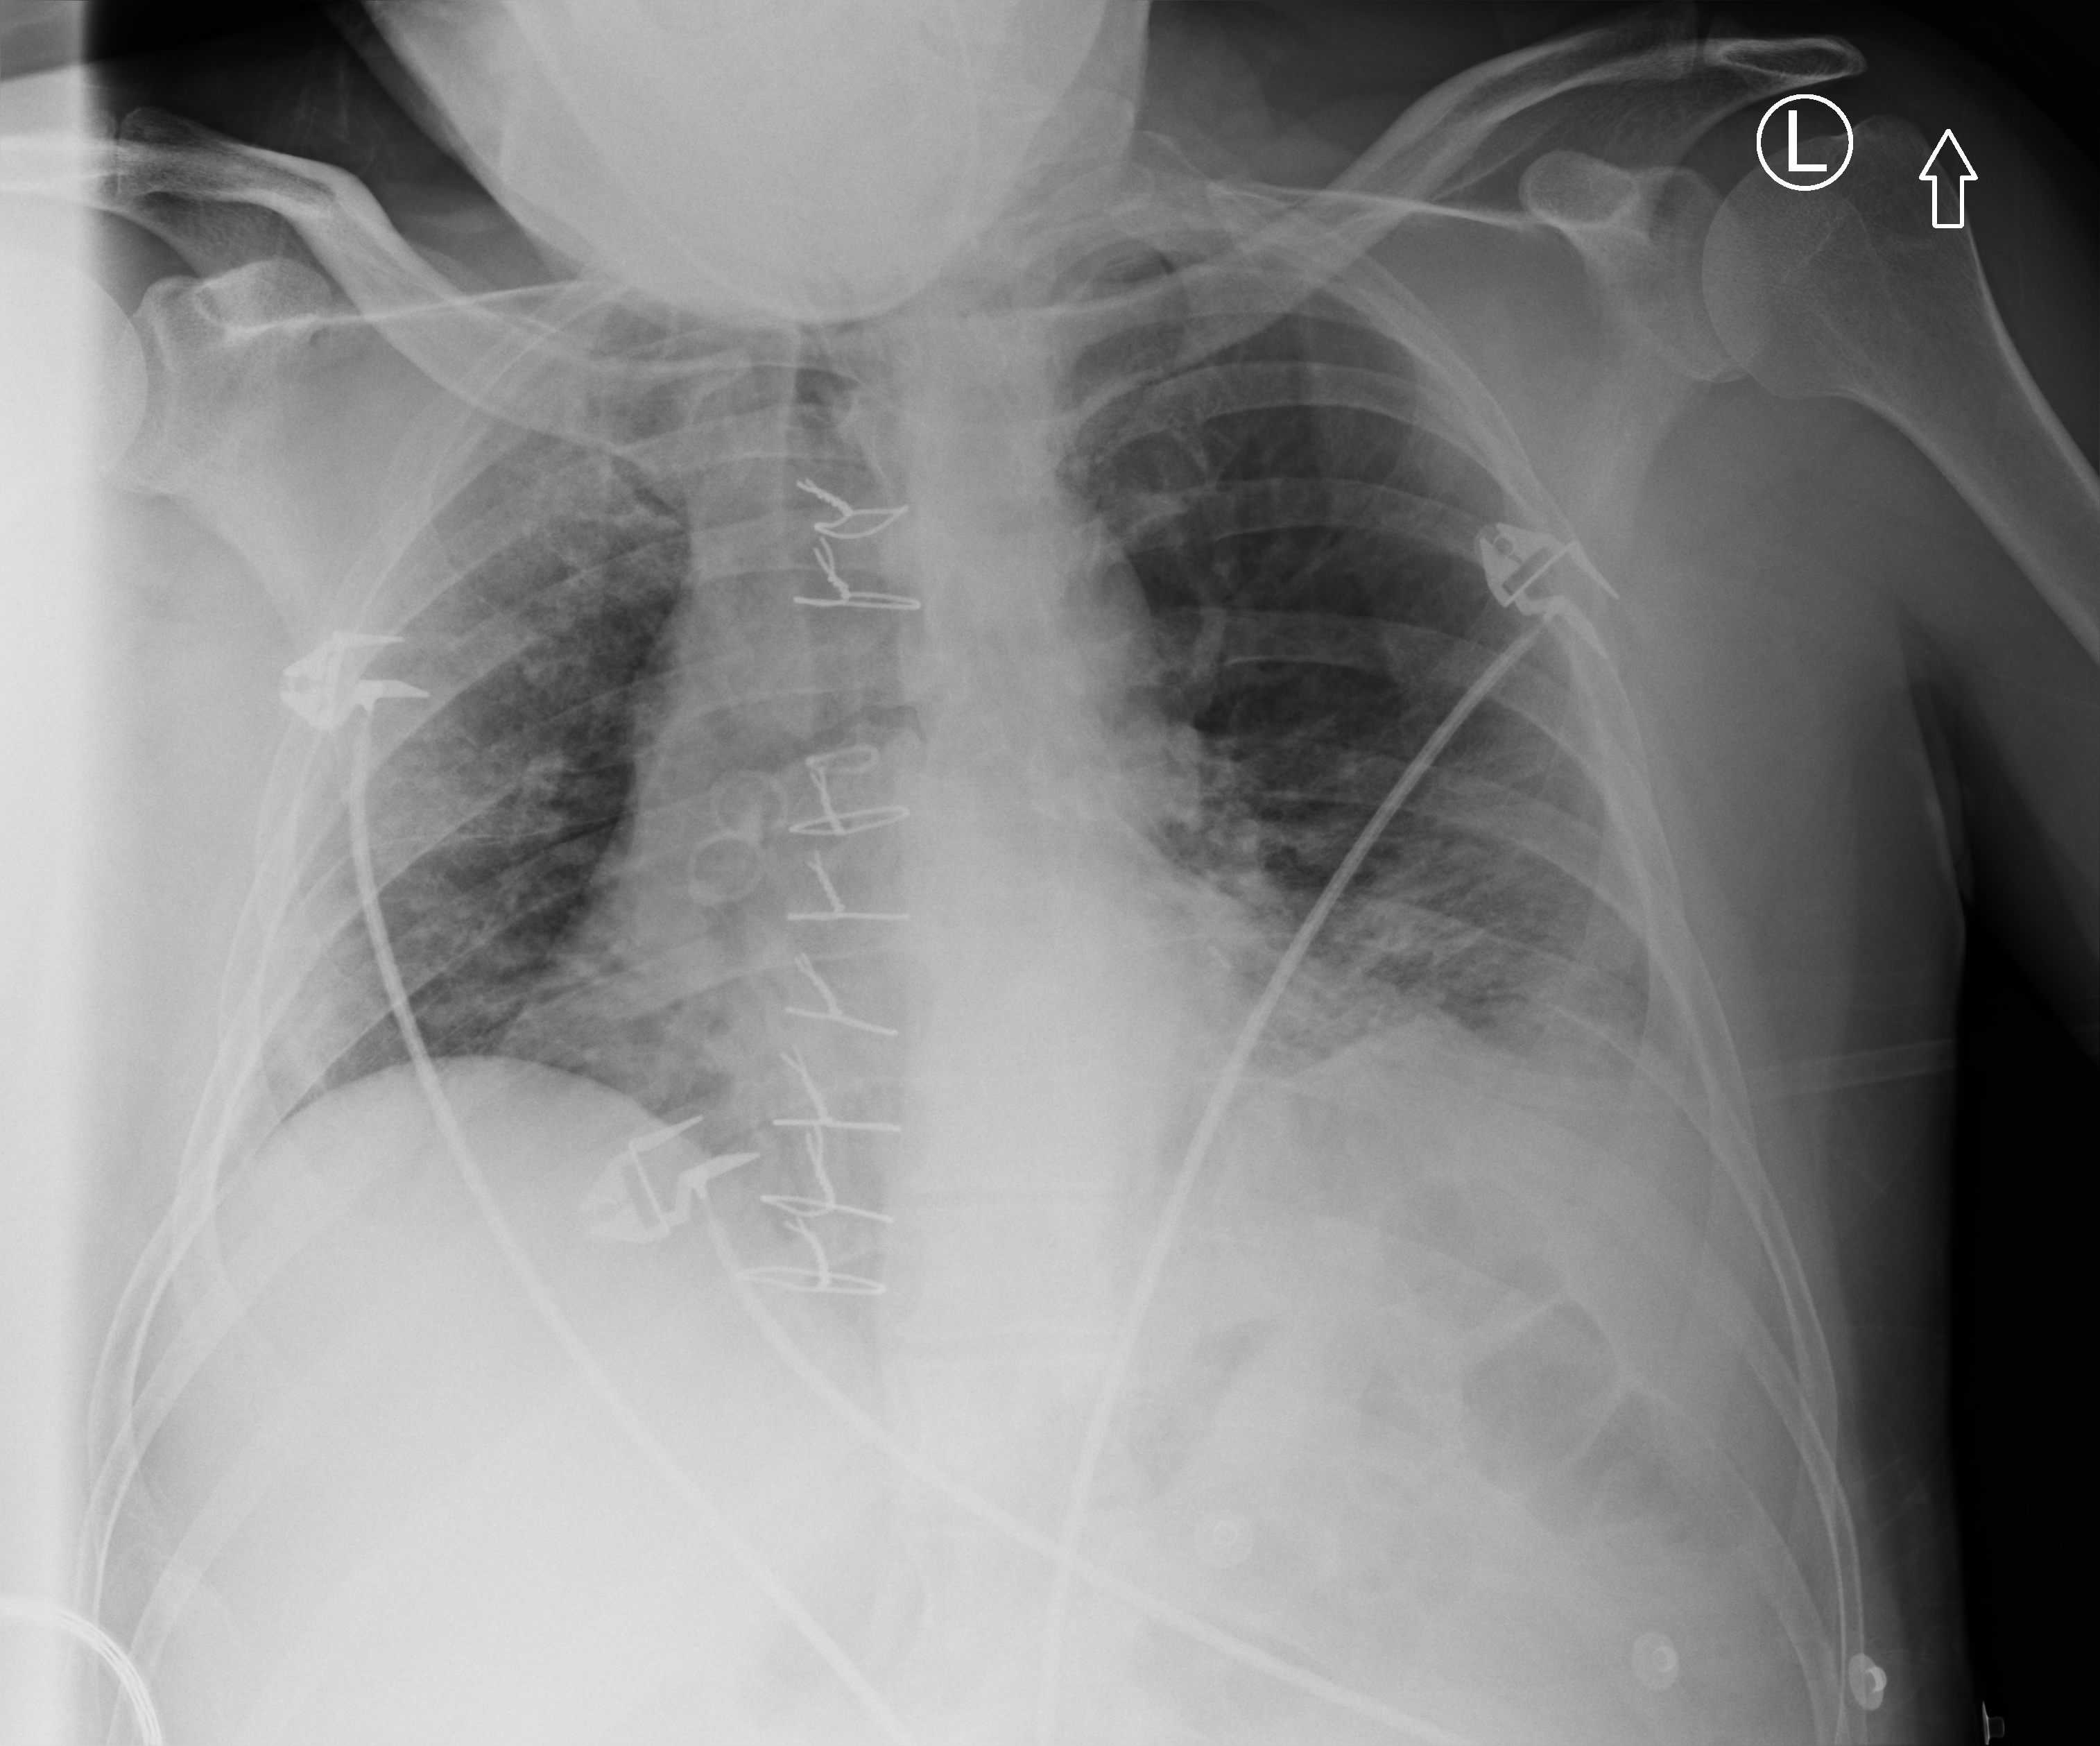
Chest X-ray, frontal view.
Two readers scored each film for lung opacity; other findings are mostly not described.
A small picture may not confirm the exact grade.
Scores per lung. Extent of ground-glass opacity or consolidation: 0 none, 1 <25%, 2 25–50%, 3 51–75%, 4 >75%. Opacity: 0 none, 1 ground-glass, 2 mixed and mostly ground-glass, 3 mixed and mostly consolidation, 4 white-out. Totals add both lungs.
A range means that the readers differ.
Right lung extent 2, opacity 1; left lung extent 2, opacity 1–2. Mean totals: extent 4 of 8, opacity 2.5 of 8.